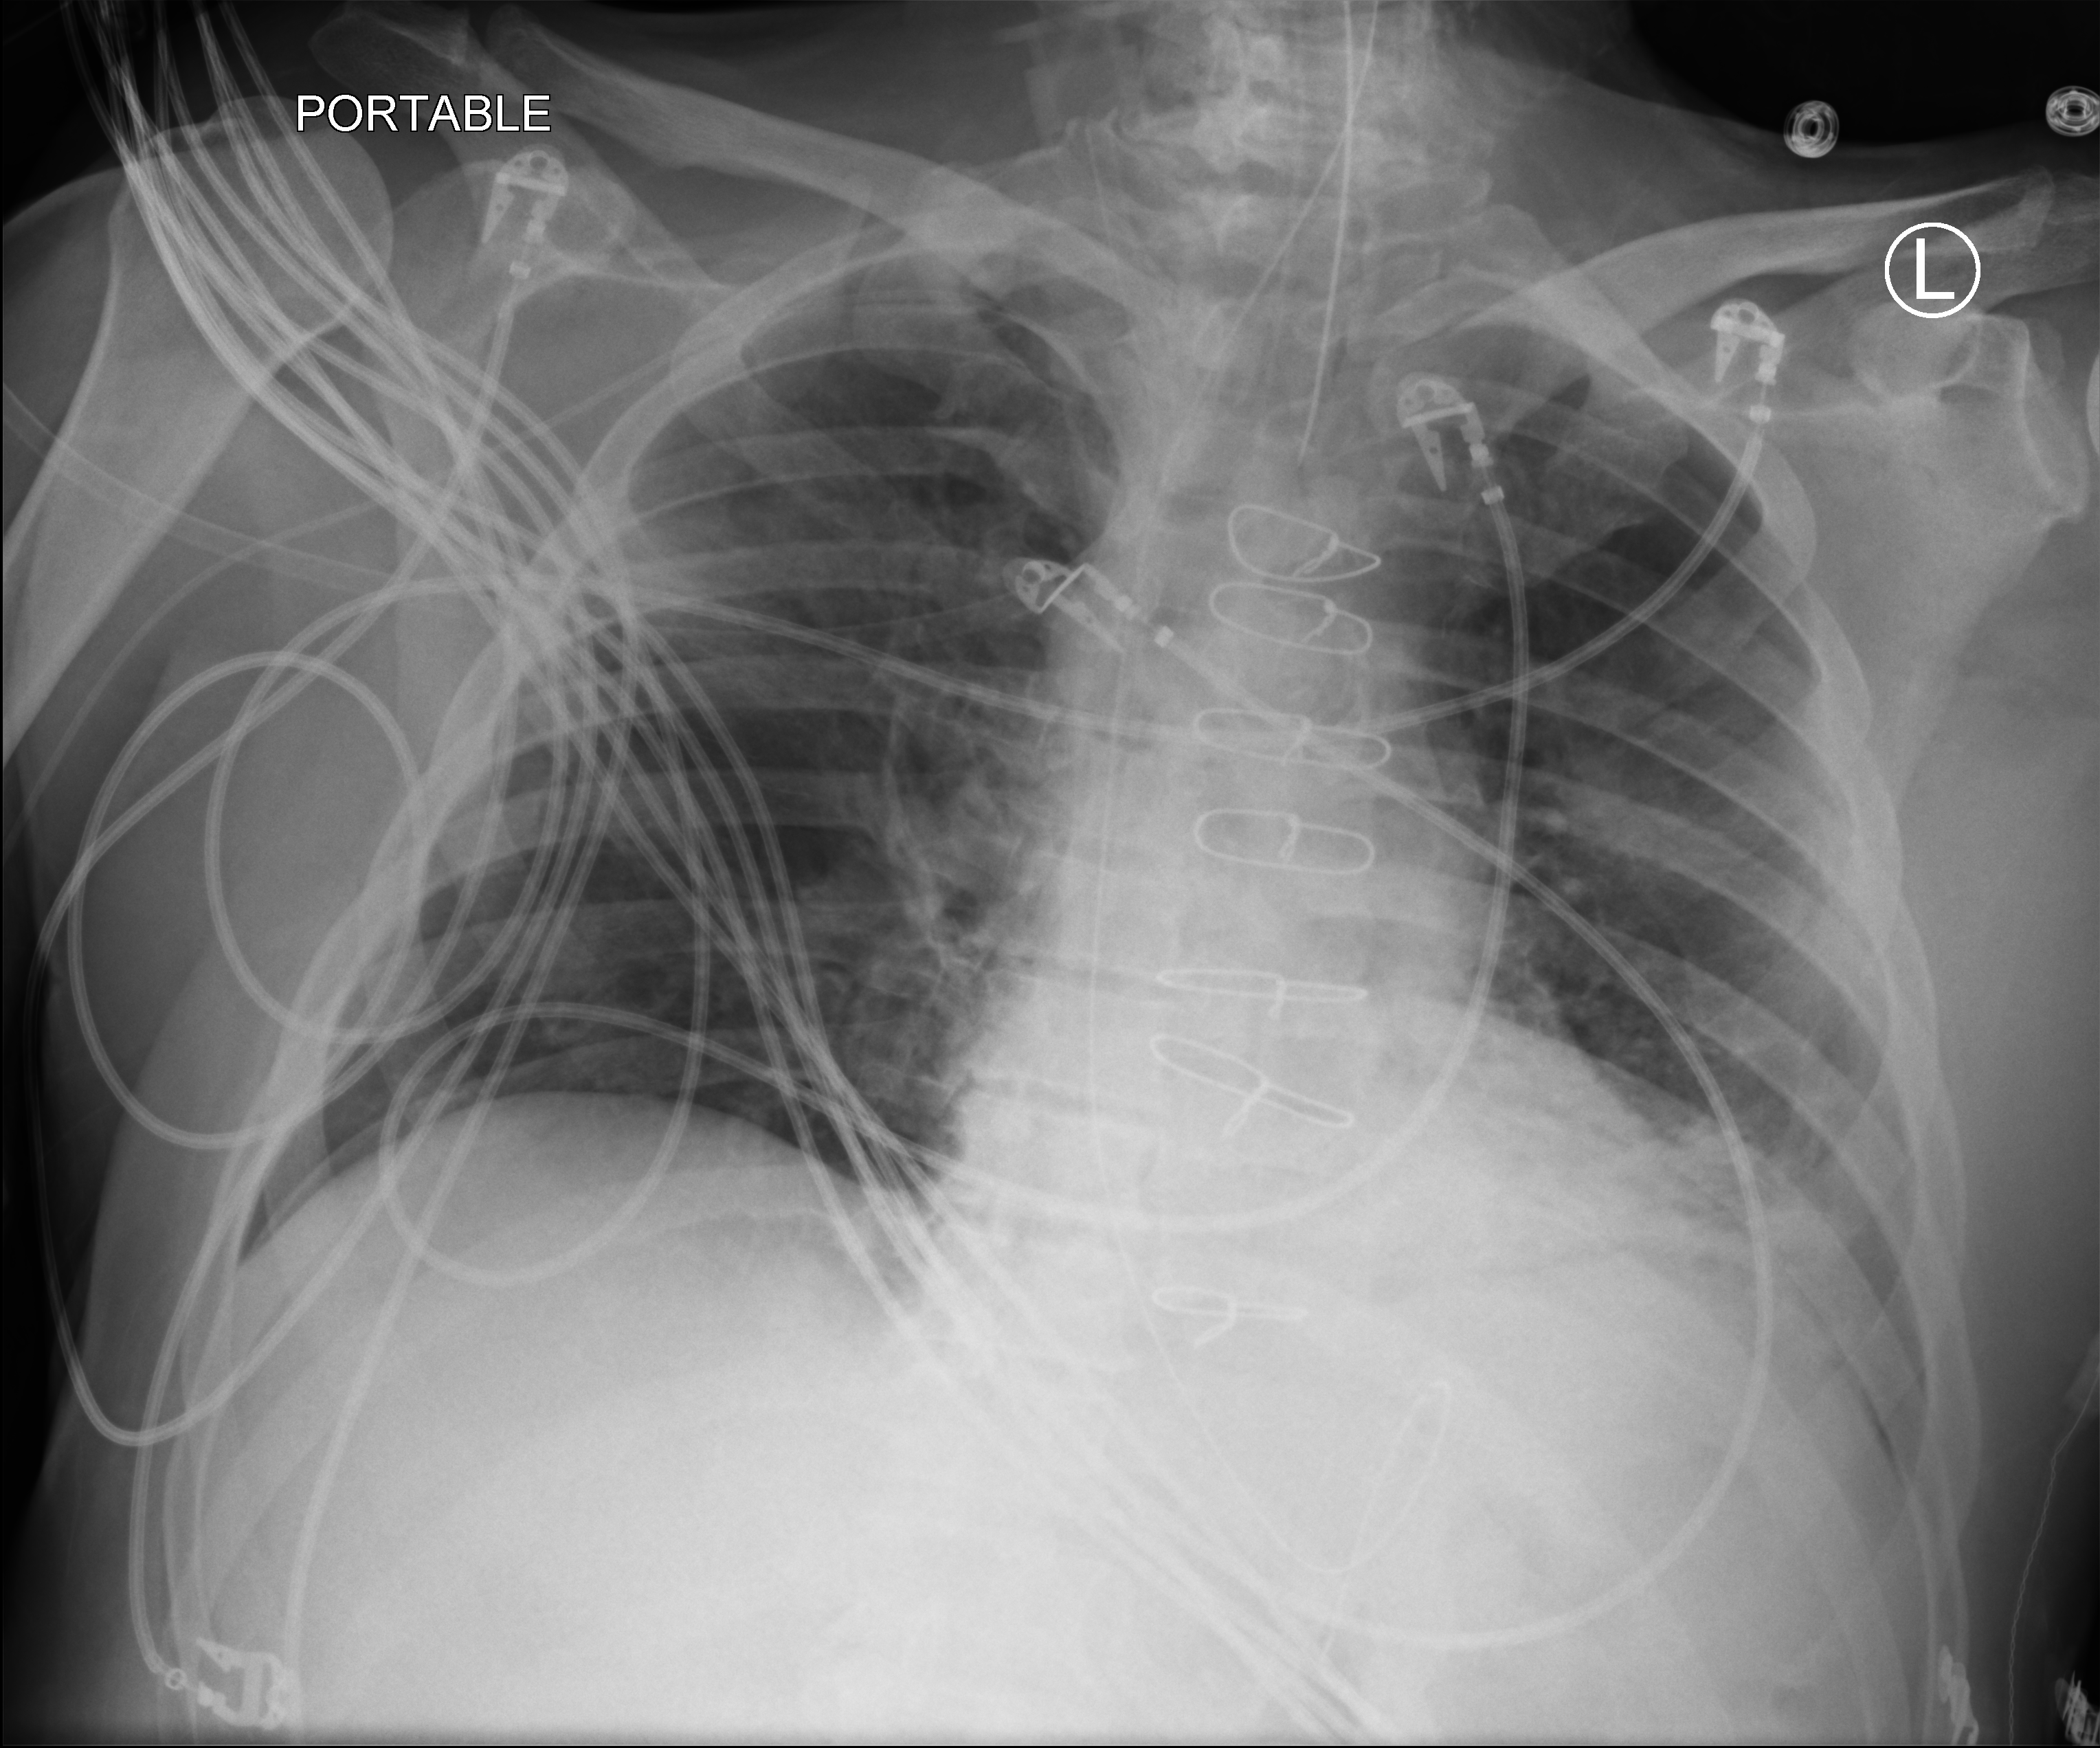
Frontal chest film.
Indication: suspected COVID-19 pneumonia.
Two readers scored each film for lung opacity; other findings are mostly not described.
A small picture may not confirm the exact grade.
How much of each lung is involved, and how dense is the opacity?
Right lung: ground-glass opacity, involving up to 50% (readers differ). Left lung: mixed opacity, mostly ground-glass, involving 25–50%.